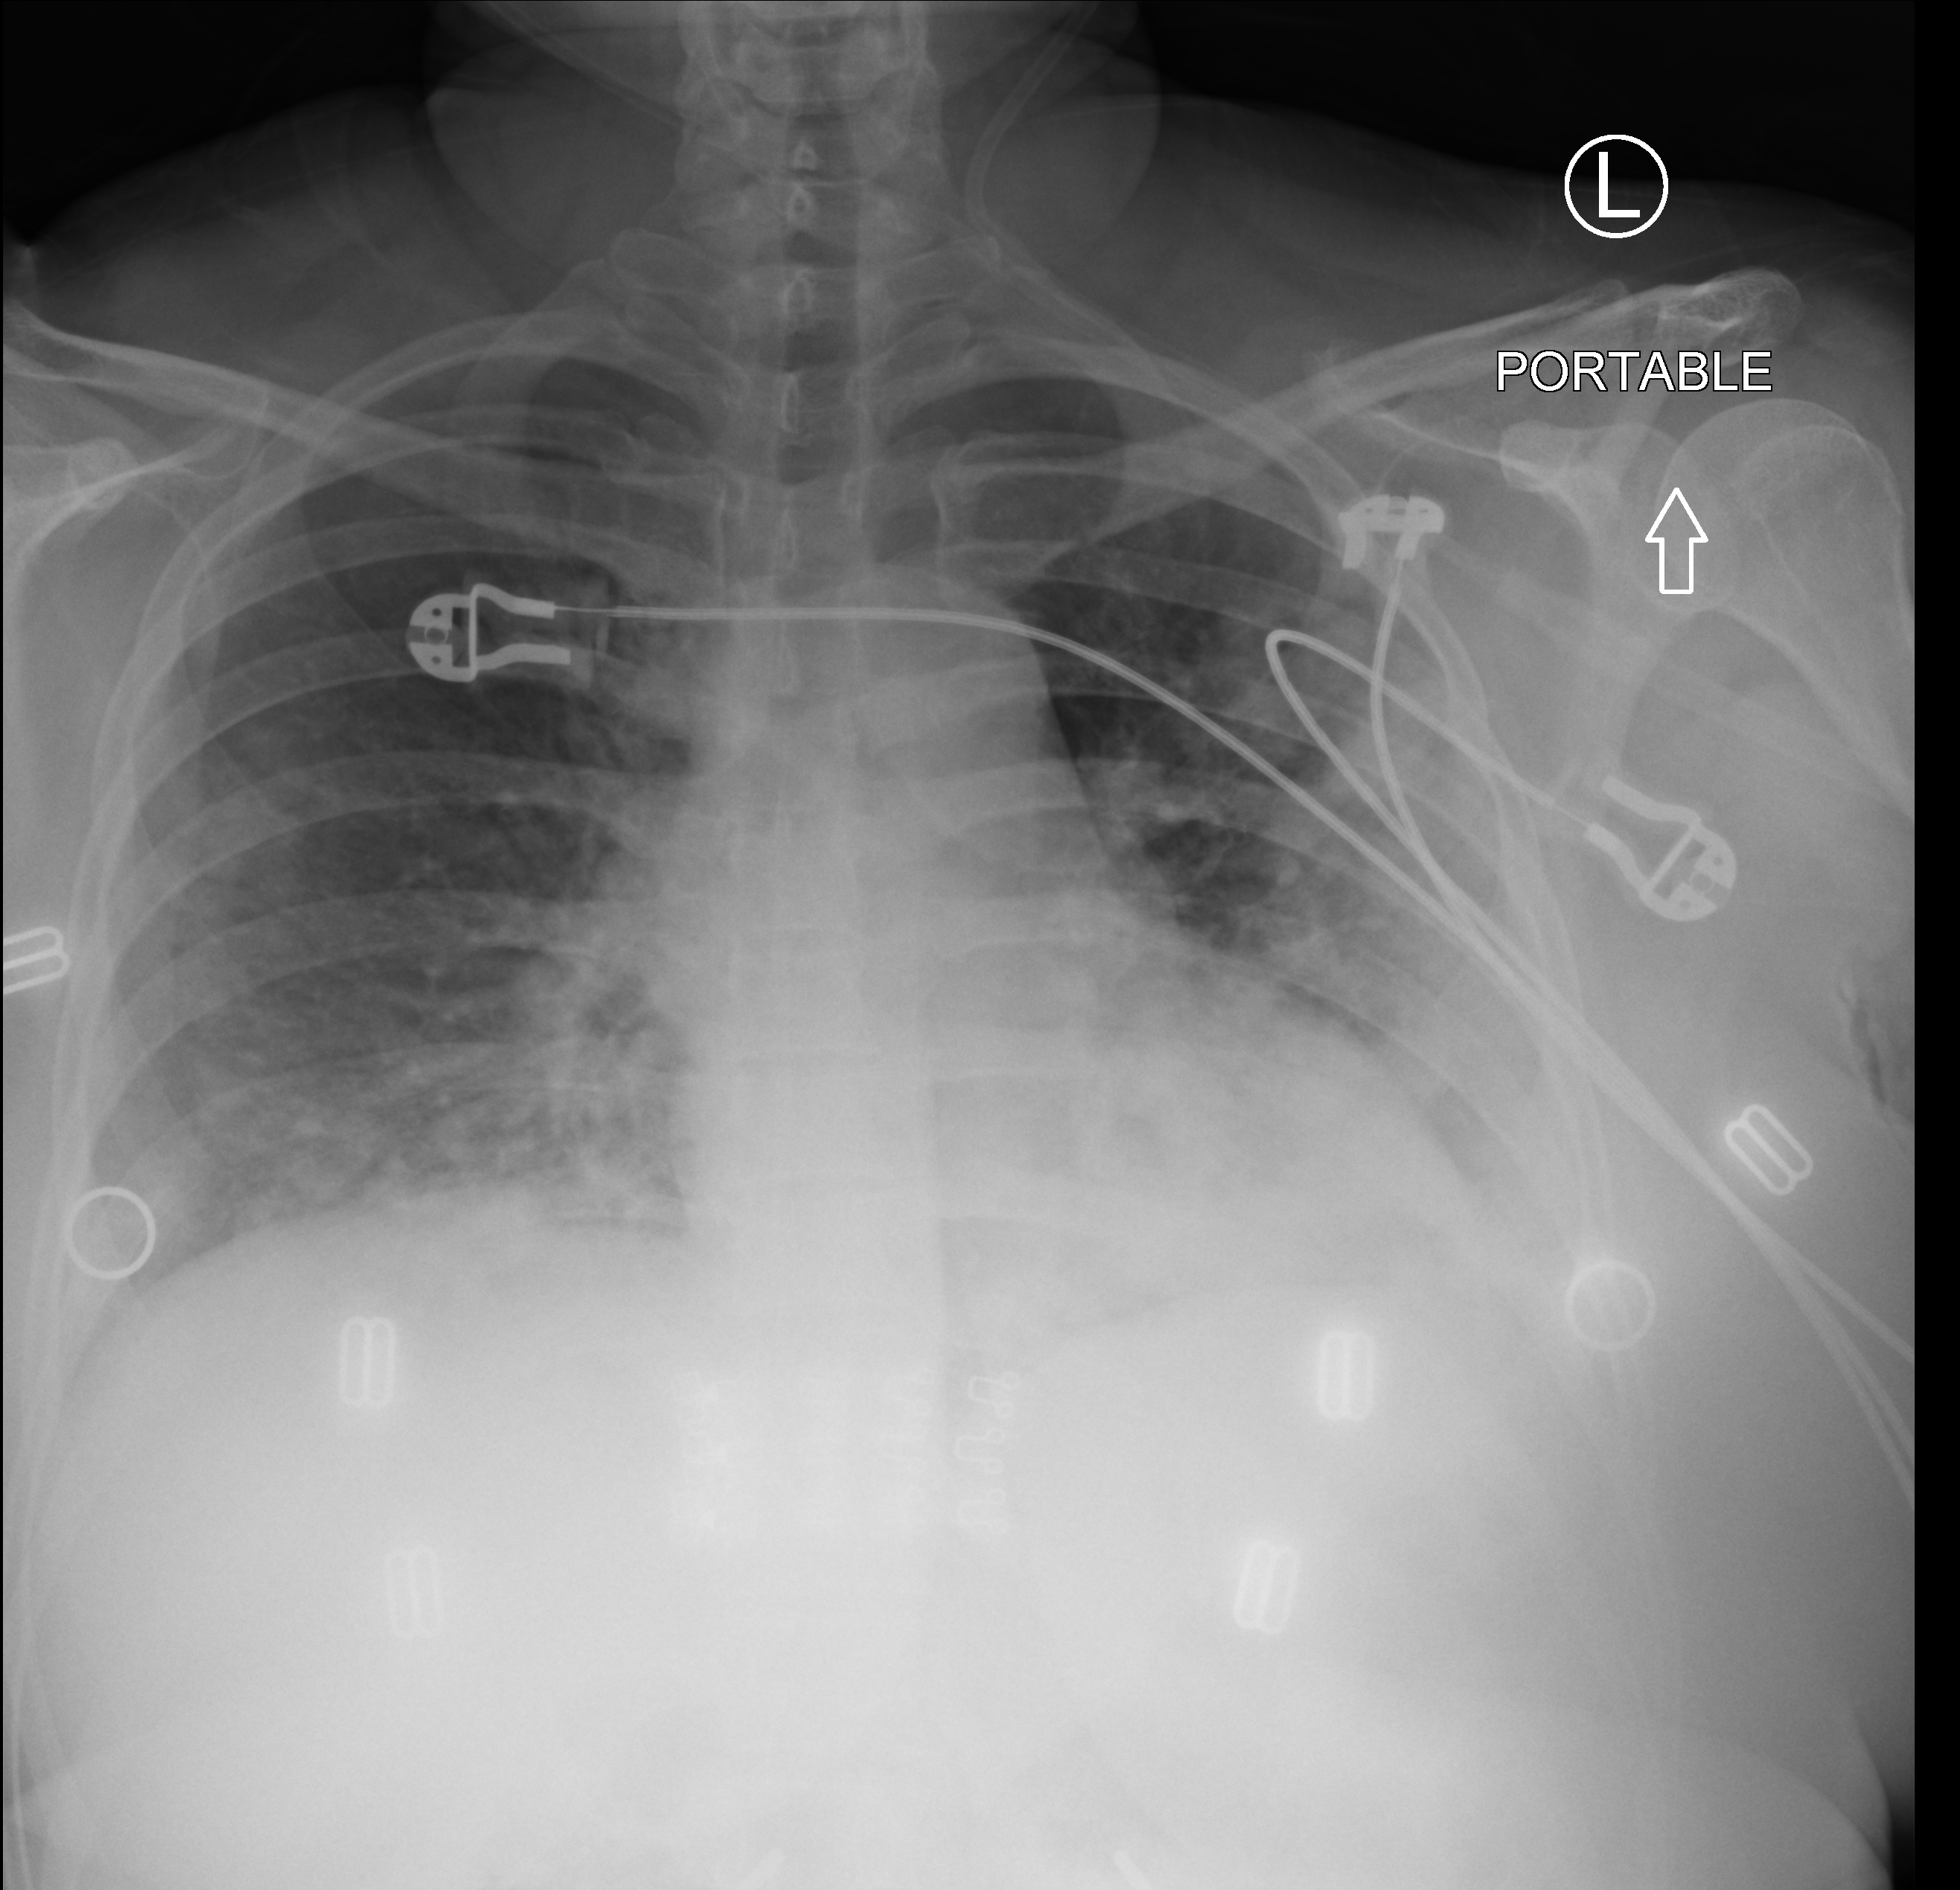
Chest X-ray, frontal view.
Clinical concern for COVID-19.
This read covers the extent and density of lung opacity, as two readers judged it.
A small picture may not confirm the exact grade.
Right lung: mixed opacity, mostly ground-glass, involving 25–50%. Left lung: mixed opacity, mostly consolidation, involving 51–75%.